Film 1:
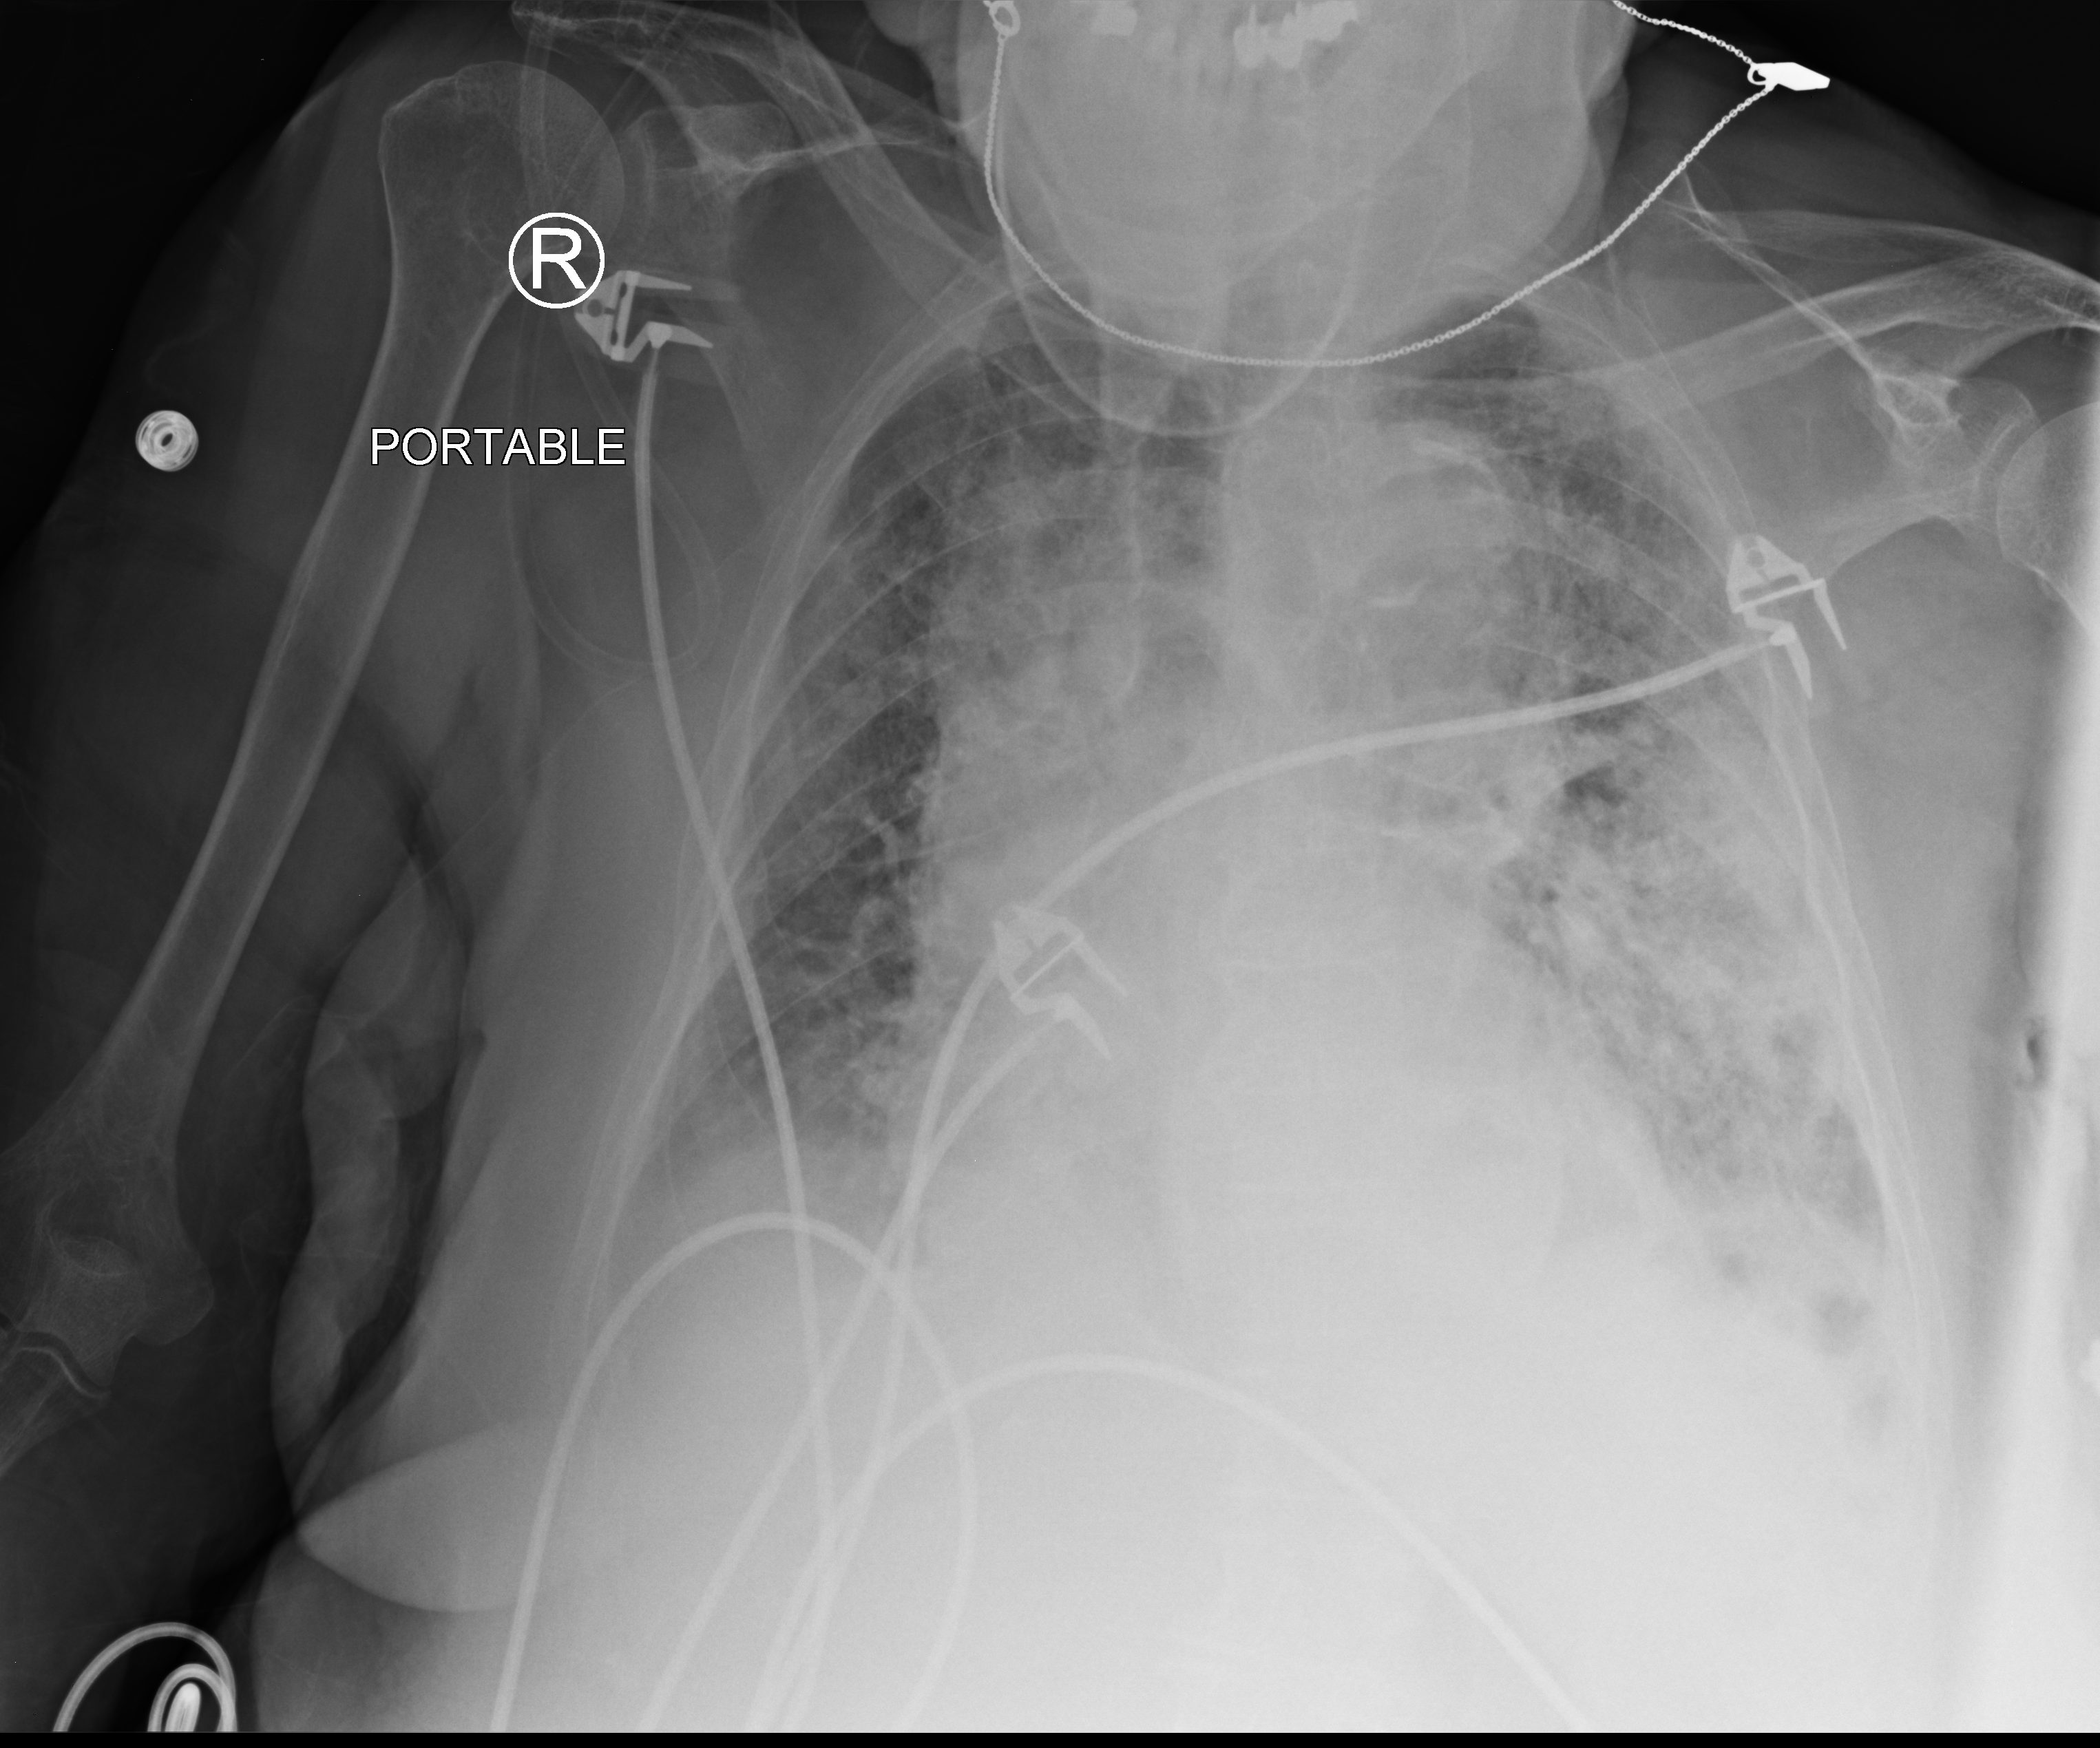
Chest X-ray, frontal view.
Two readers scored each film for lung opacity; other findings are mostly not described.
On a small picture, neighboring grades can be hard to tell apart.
Right lung: one reader saw mixed opacity, mostly ground-glass, involving 25–50%; the other saw ground-glass opacity, involving under 25%. Left lung: mixed opacity, mostly consolidation, involving over 75%.
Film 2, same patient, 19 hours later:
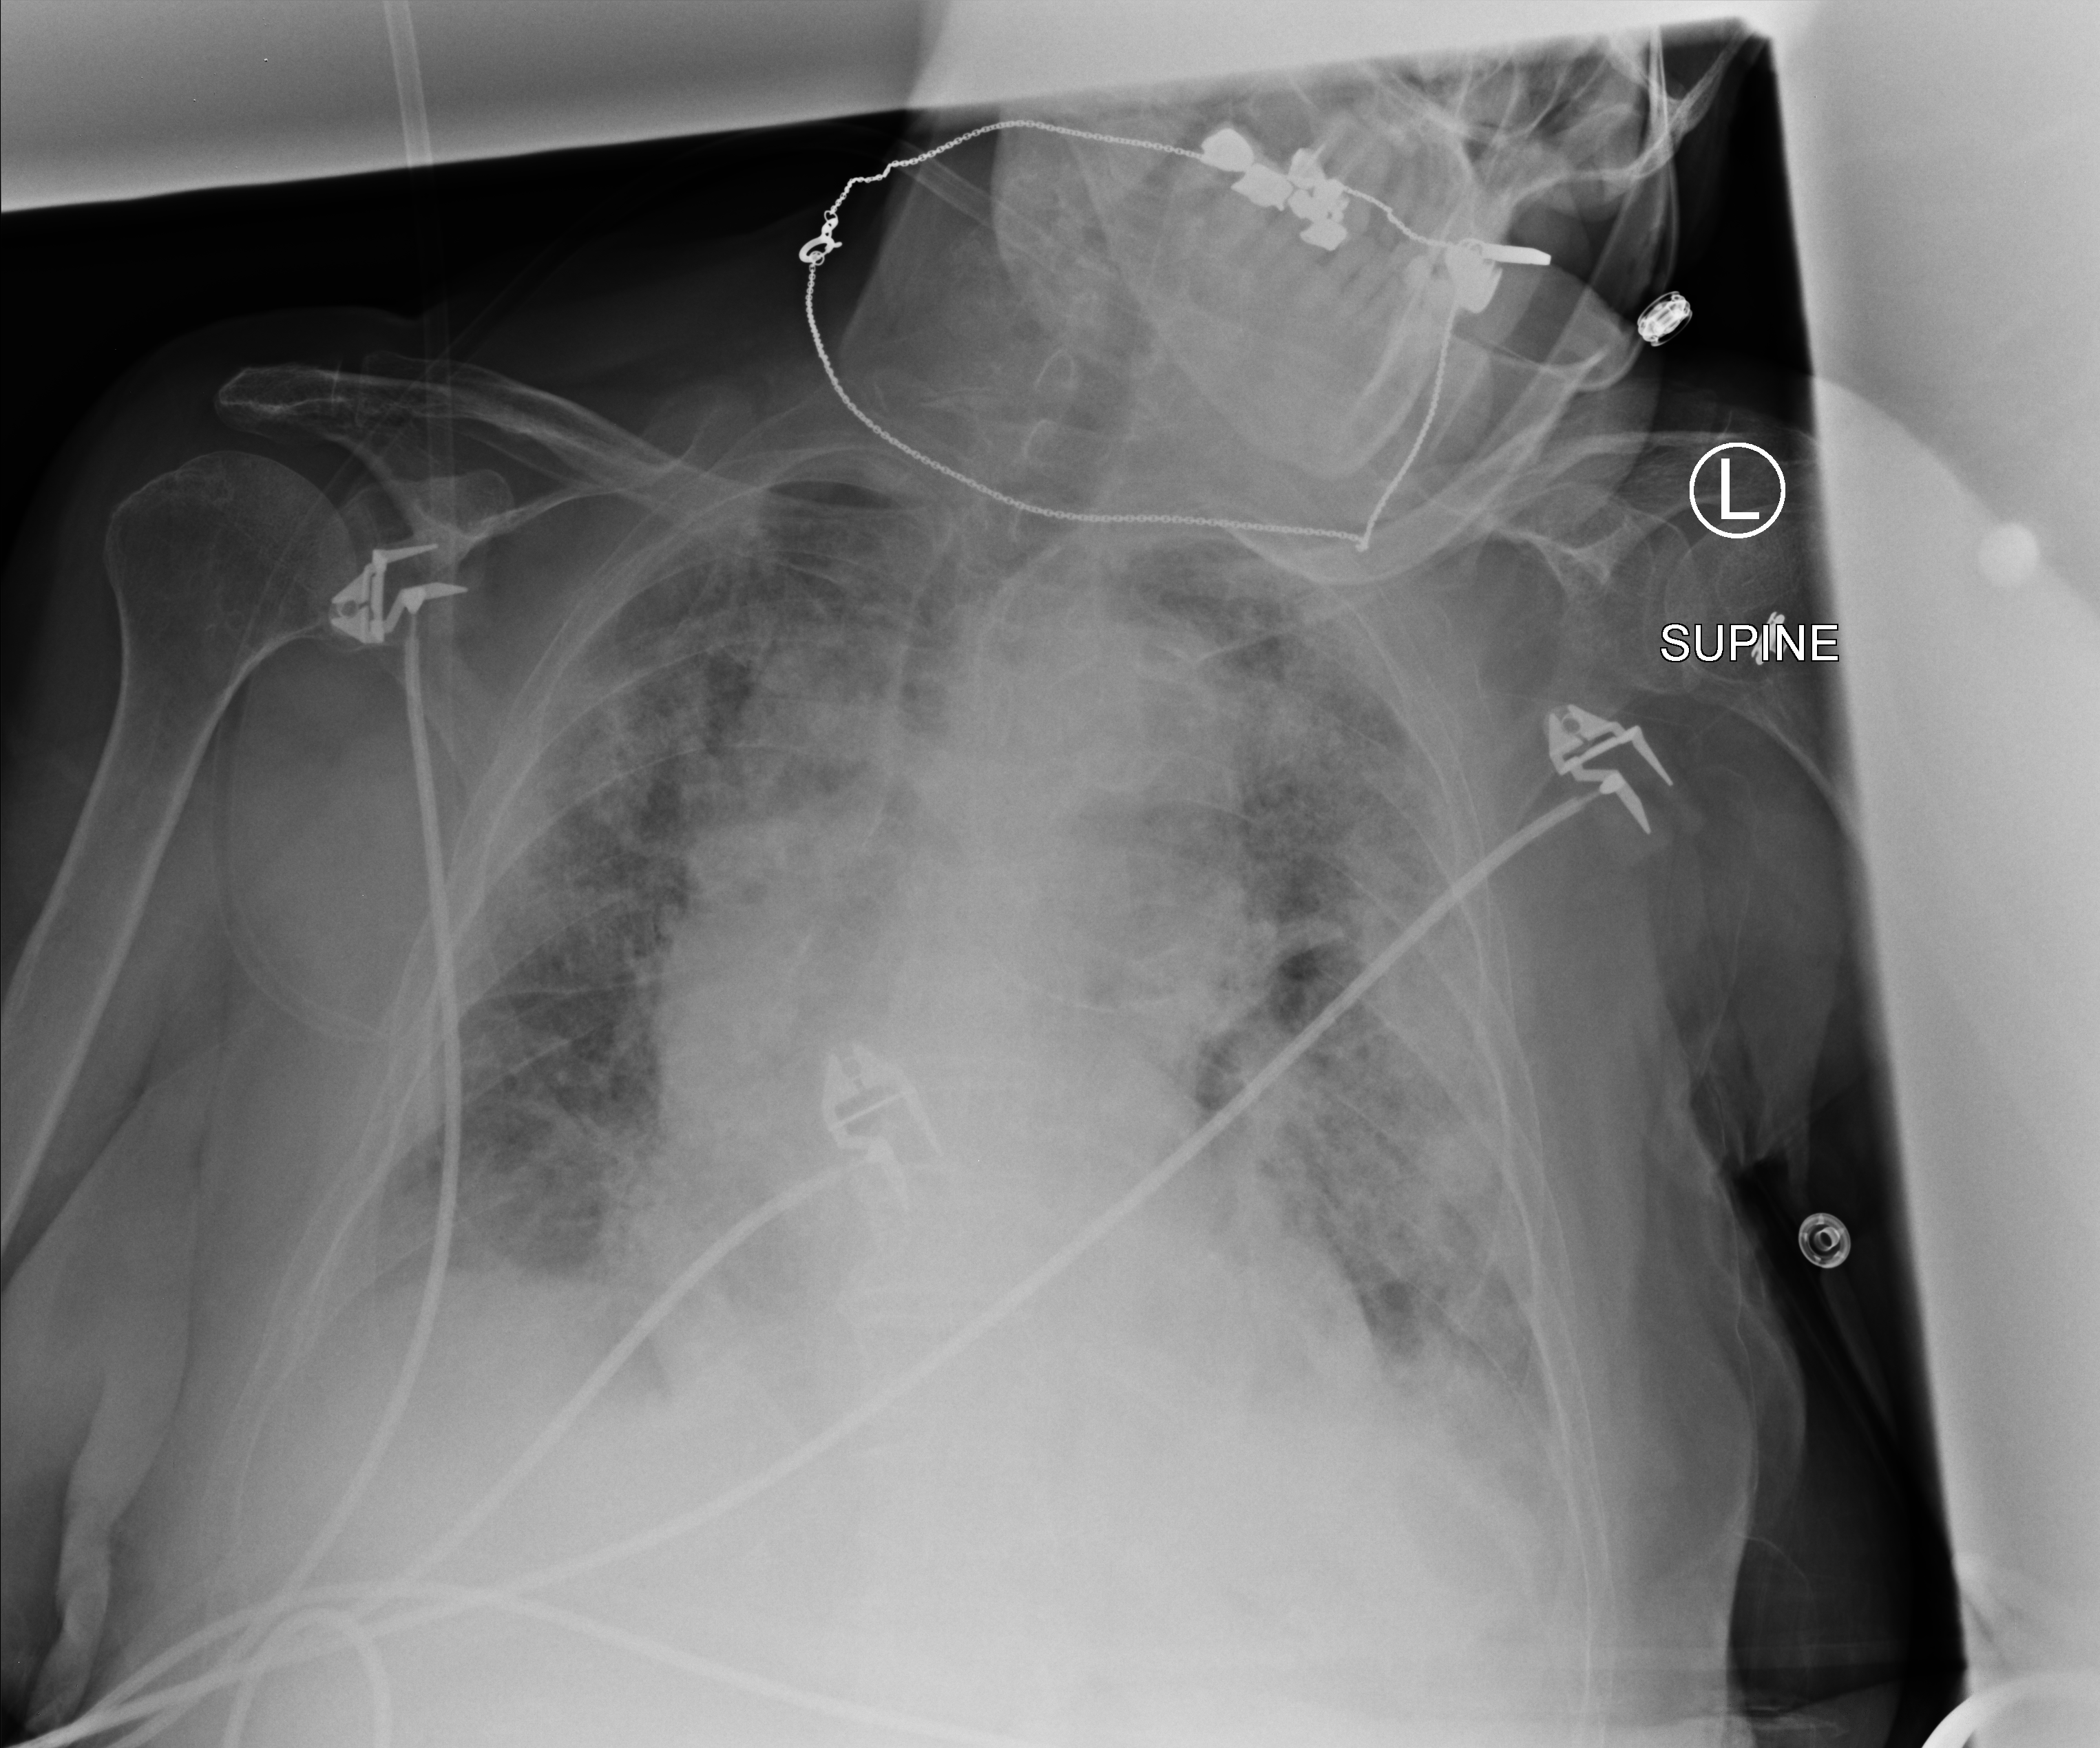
Right lung: mixed opacity, mostly ground-glass, involving 25–75% (readers differ). Left lung: one reader saw the densest grade of opacity (grade 4, white-out), involving over 75%; the other saw mixed opacity, mostly consolidation, involving 51–75%.
Mean total extent rose from 5.5 of 8 on the first film to 6 on the last.